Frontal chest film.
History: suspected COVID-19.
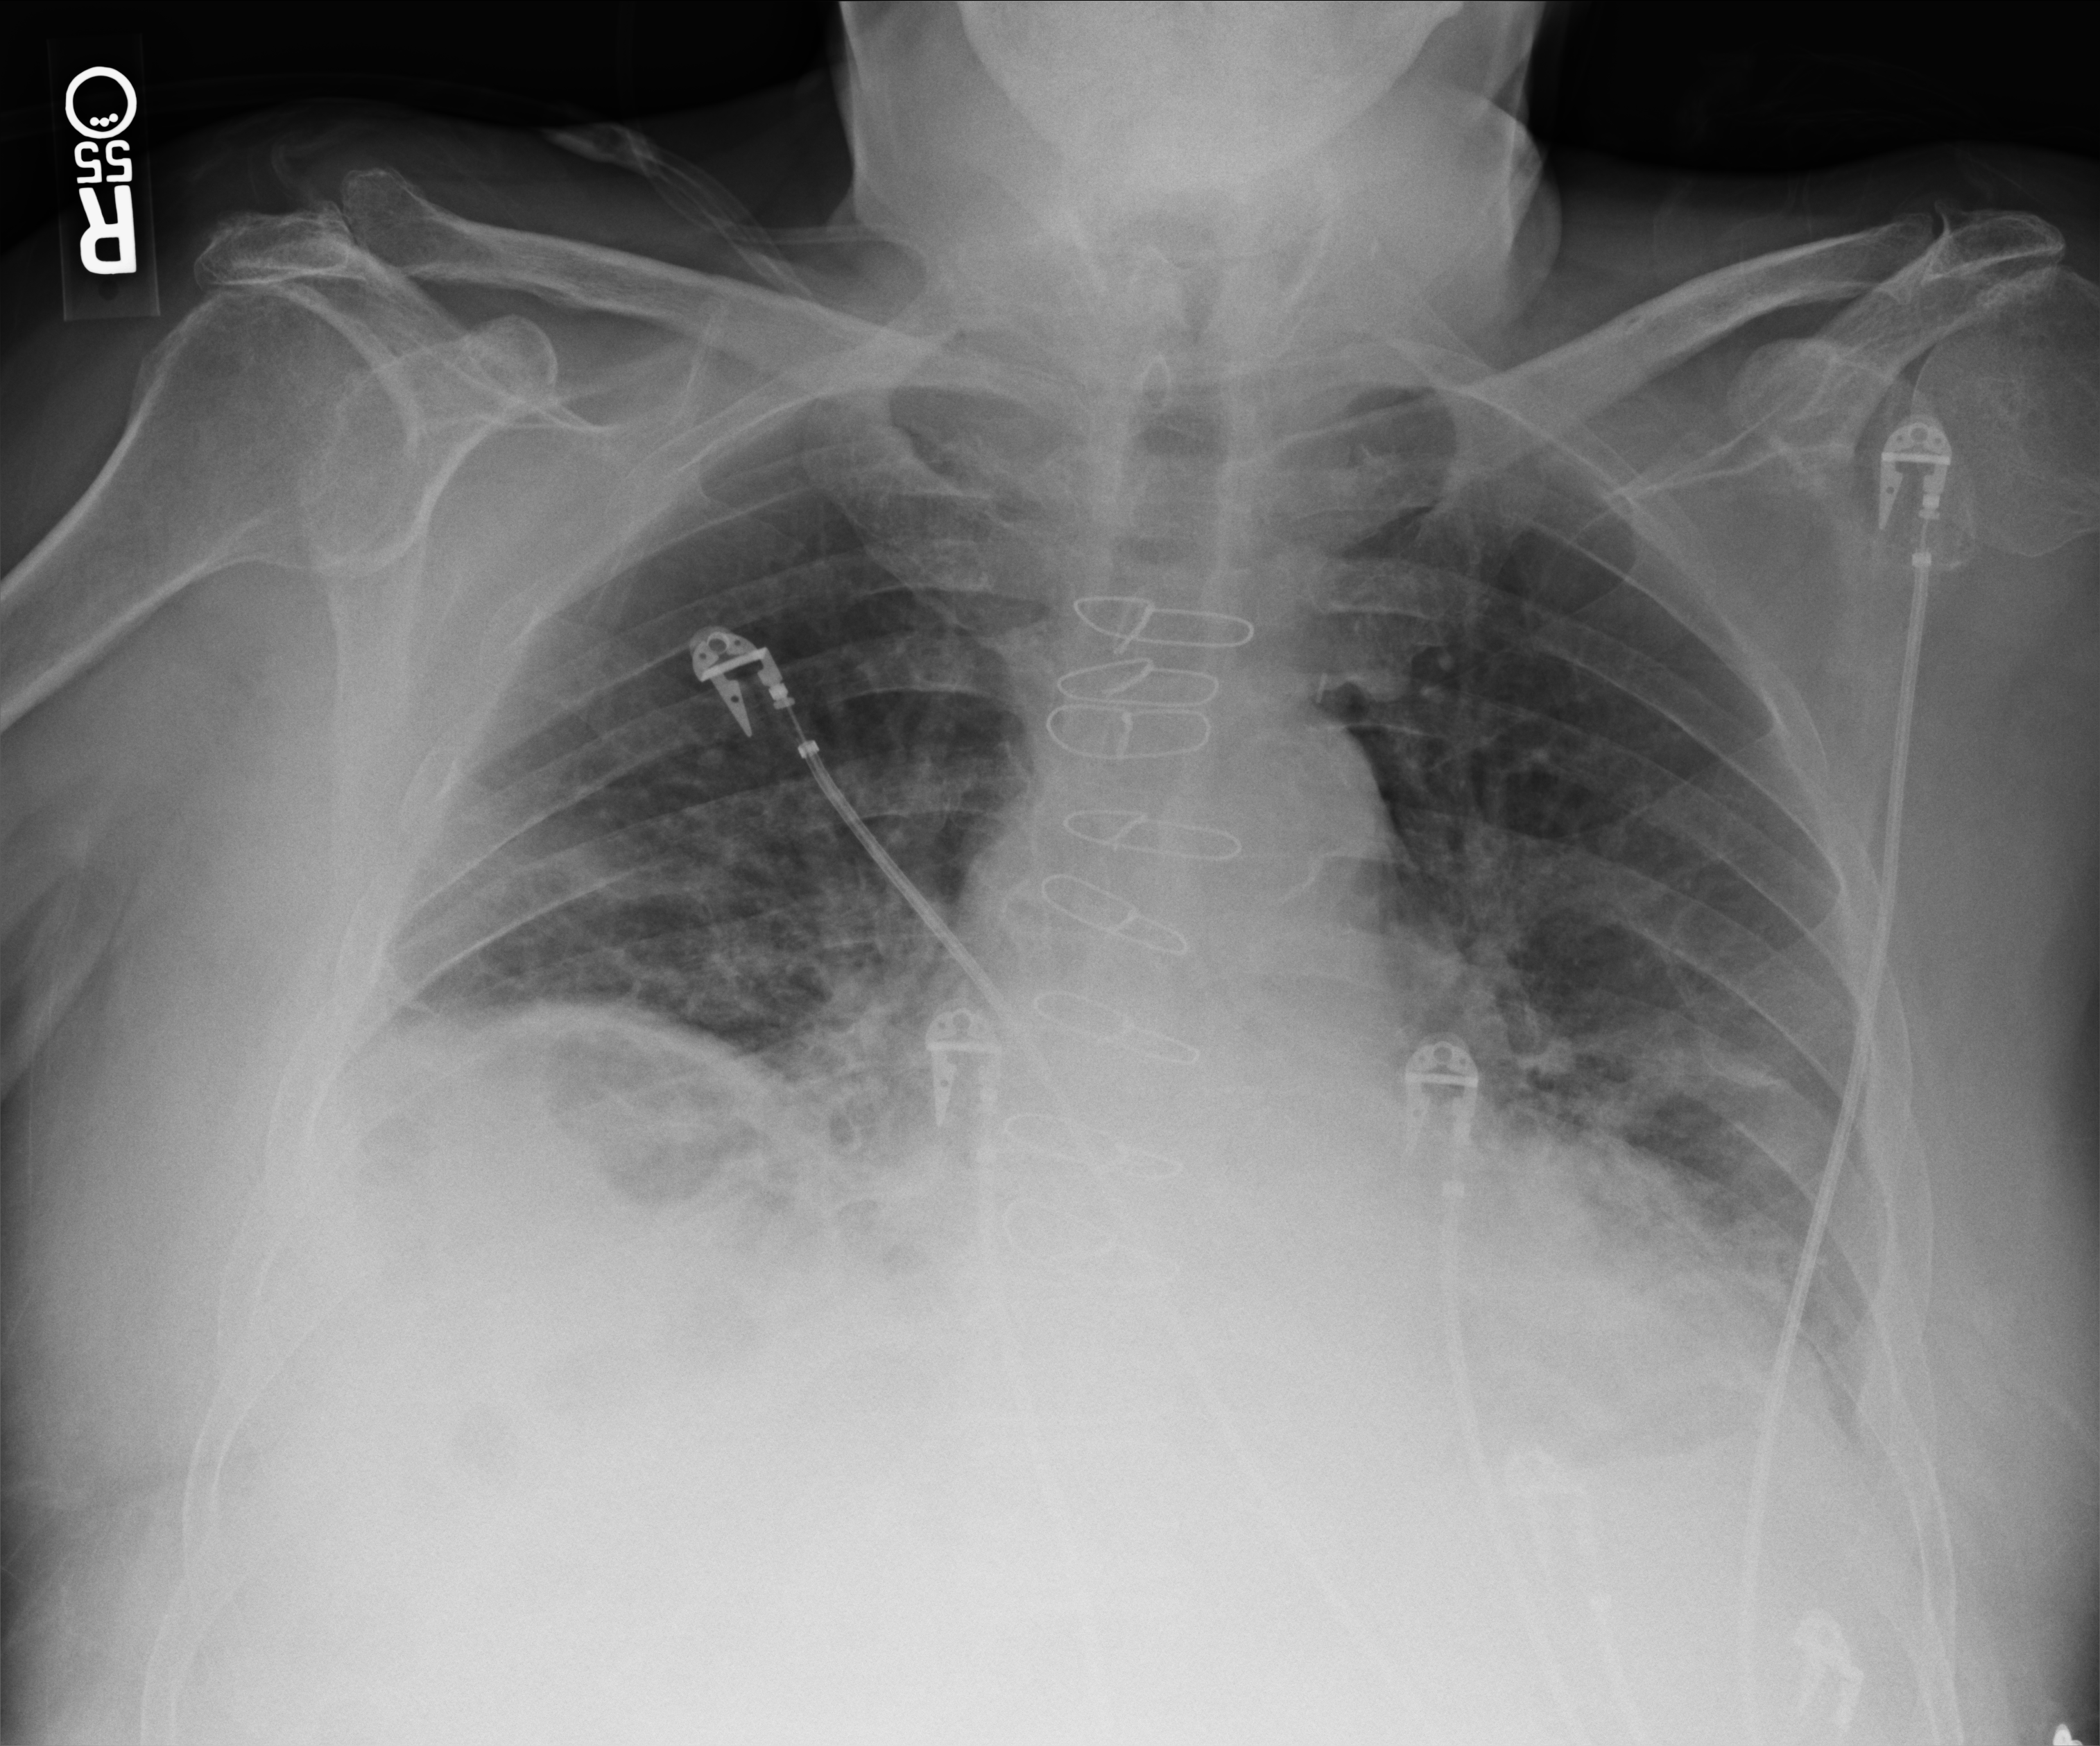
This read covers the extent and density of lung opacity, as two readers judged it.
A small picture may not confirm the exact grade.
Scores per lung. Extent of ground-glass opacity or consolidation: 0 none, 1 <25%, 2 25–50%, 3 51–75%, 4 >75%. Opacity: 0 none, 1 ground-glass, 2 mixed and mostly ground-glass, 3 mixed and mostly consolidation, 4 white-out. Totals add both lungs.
Reader 1: extent right 1, left 1 (total 2); opacity right 1, left 1 (total 2).
Reader 2: extent right 1, left 2 (total 3); opacity right 1, left 1 (total 2).